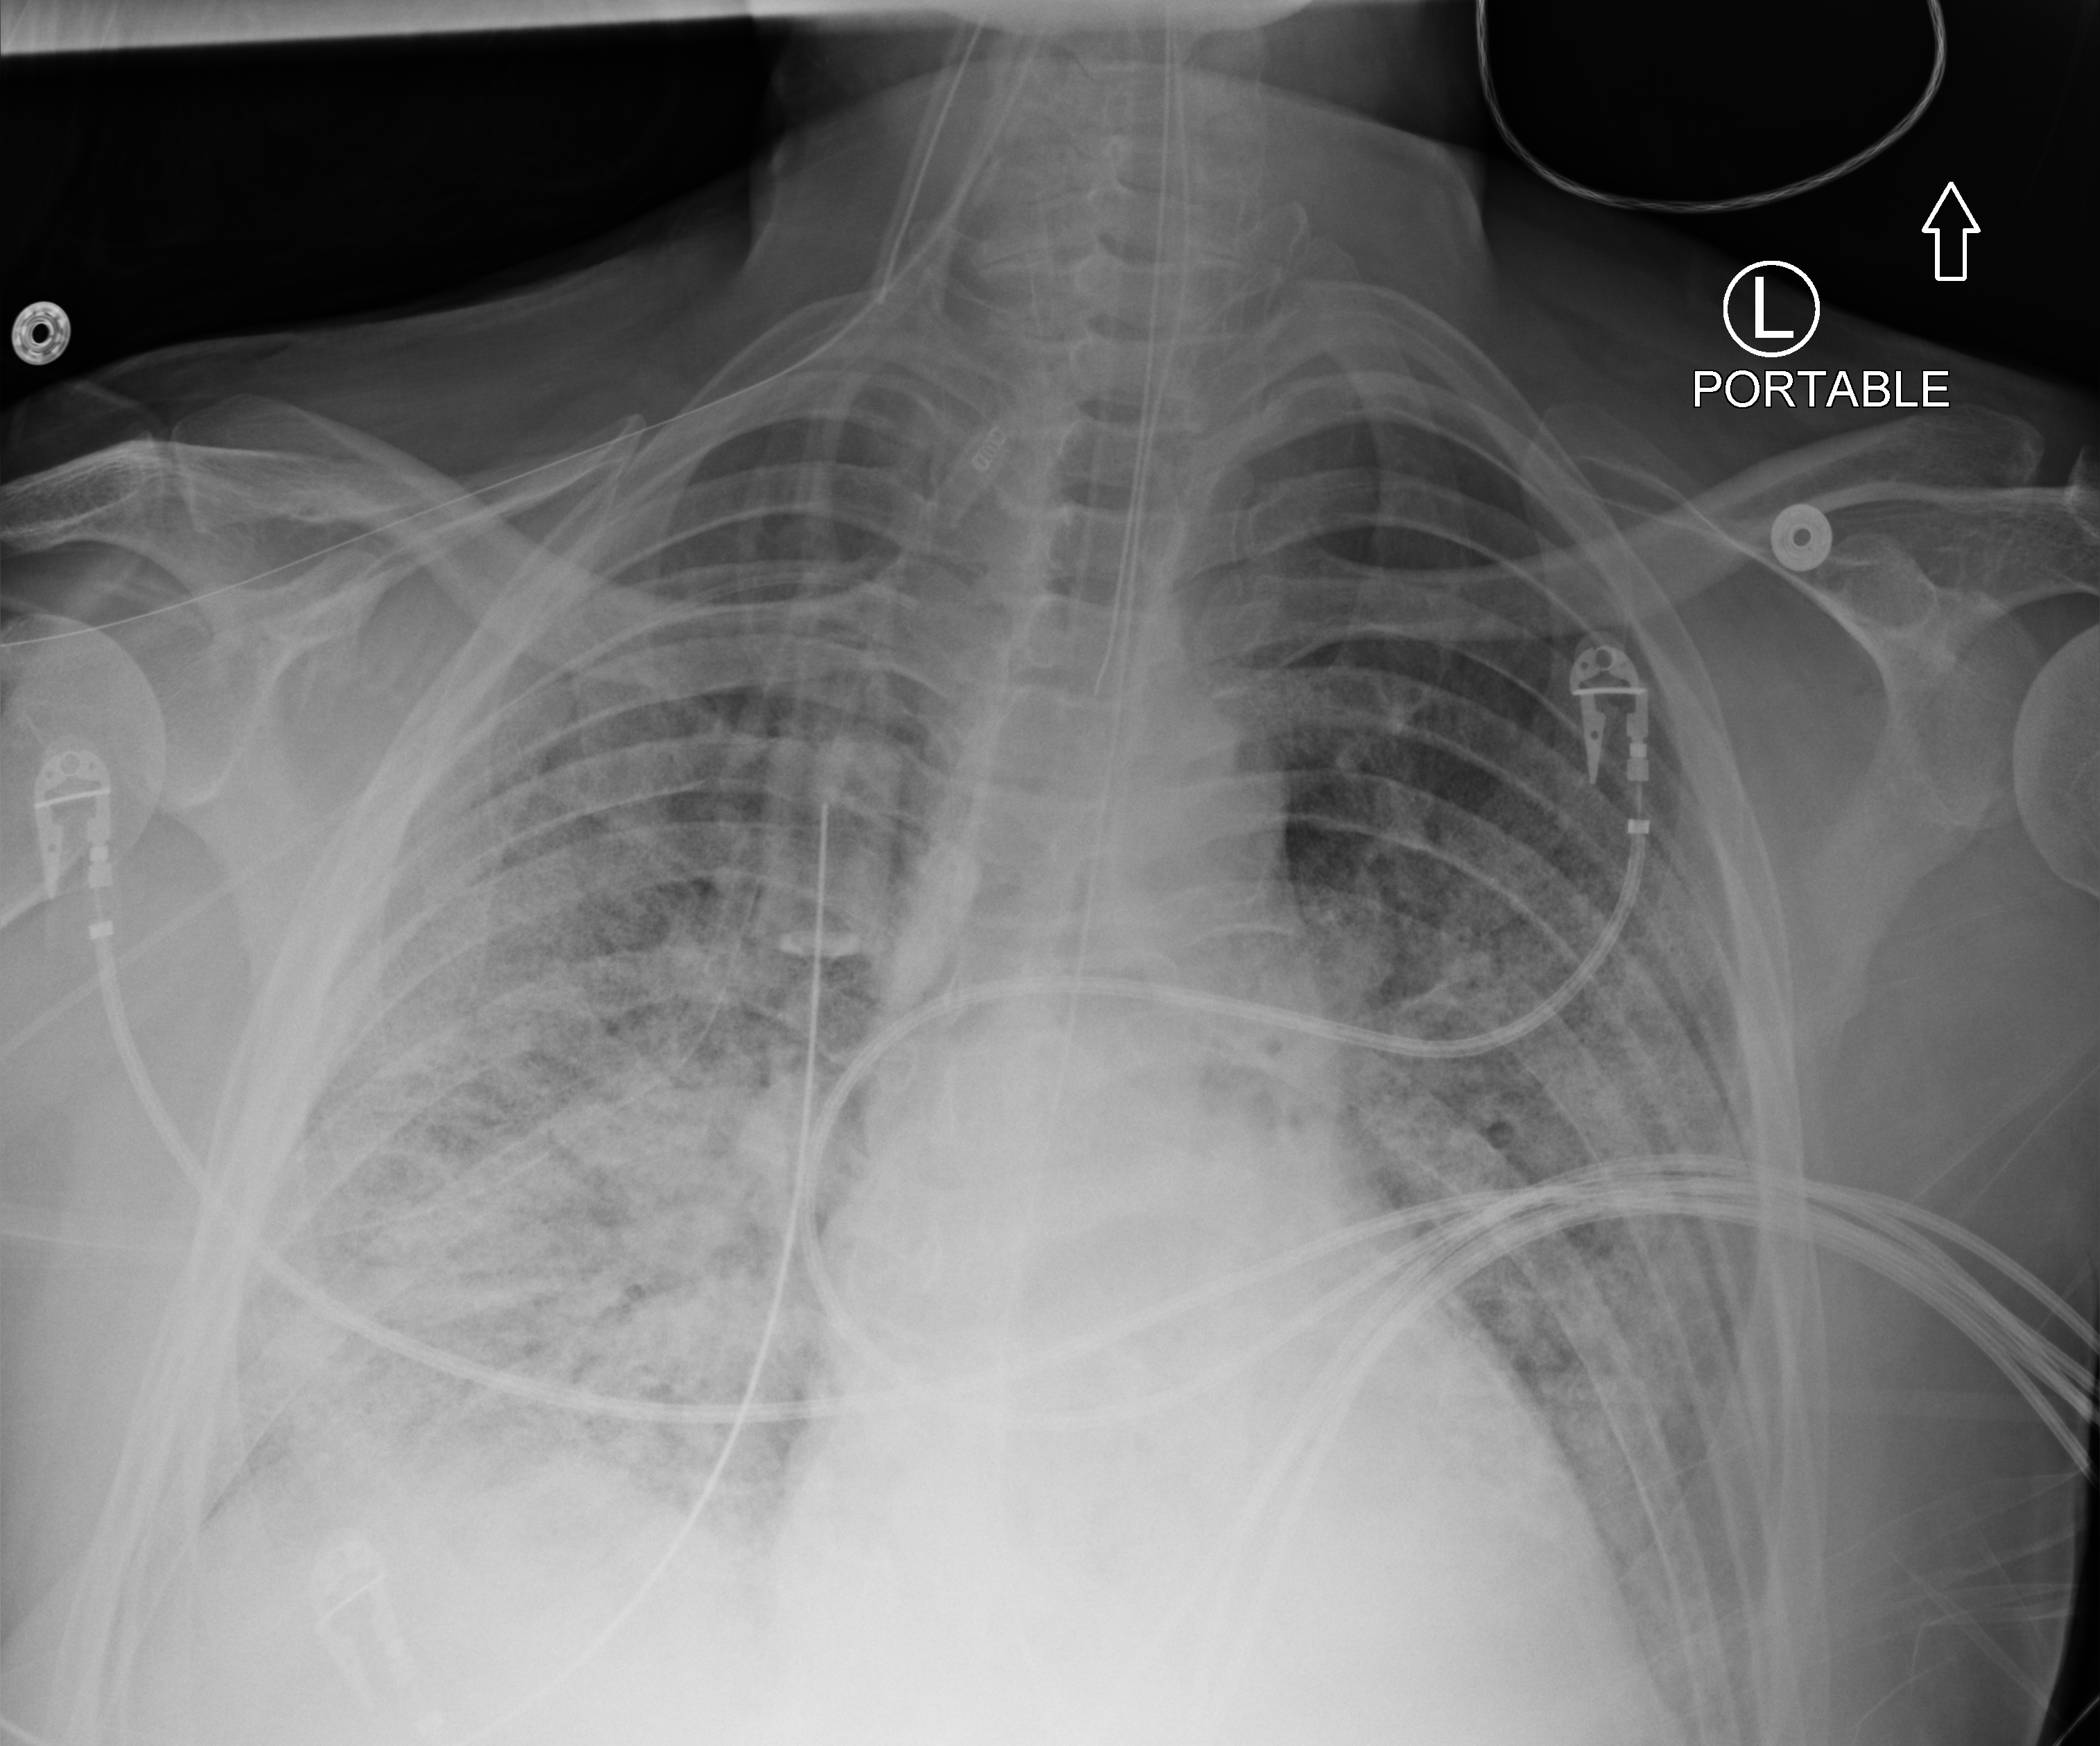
Frontal chest film.
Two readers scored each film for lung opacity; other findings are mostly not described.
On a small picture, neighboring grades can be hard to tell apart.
Right lung: mixed opacity, mostly consolidation, involving 51–100% (readers differ). Left lung: mixed opacity, mostly consolidation, involving 51–100% (readers differ).